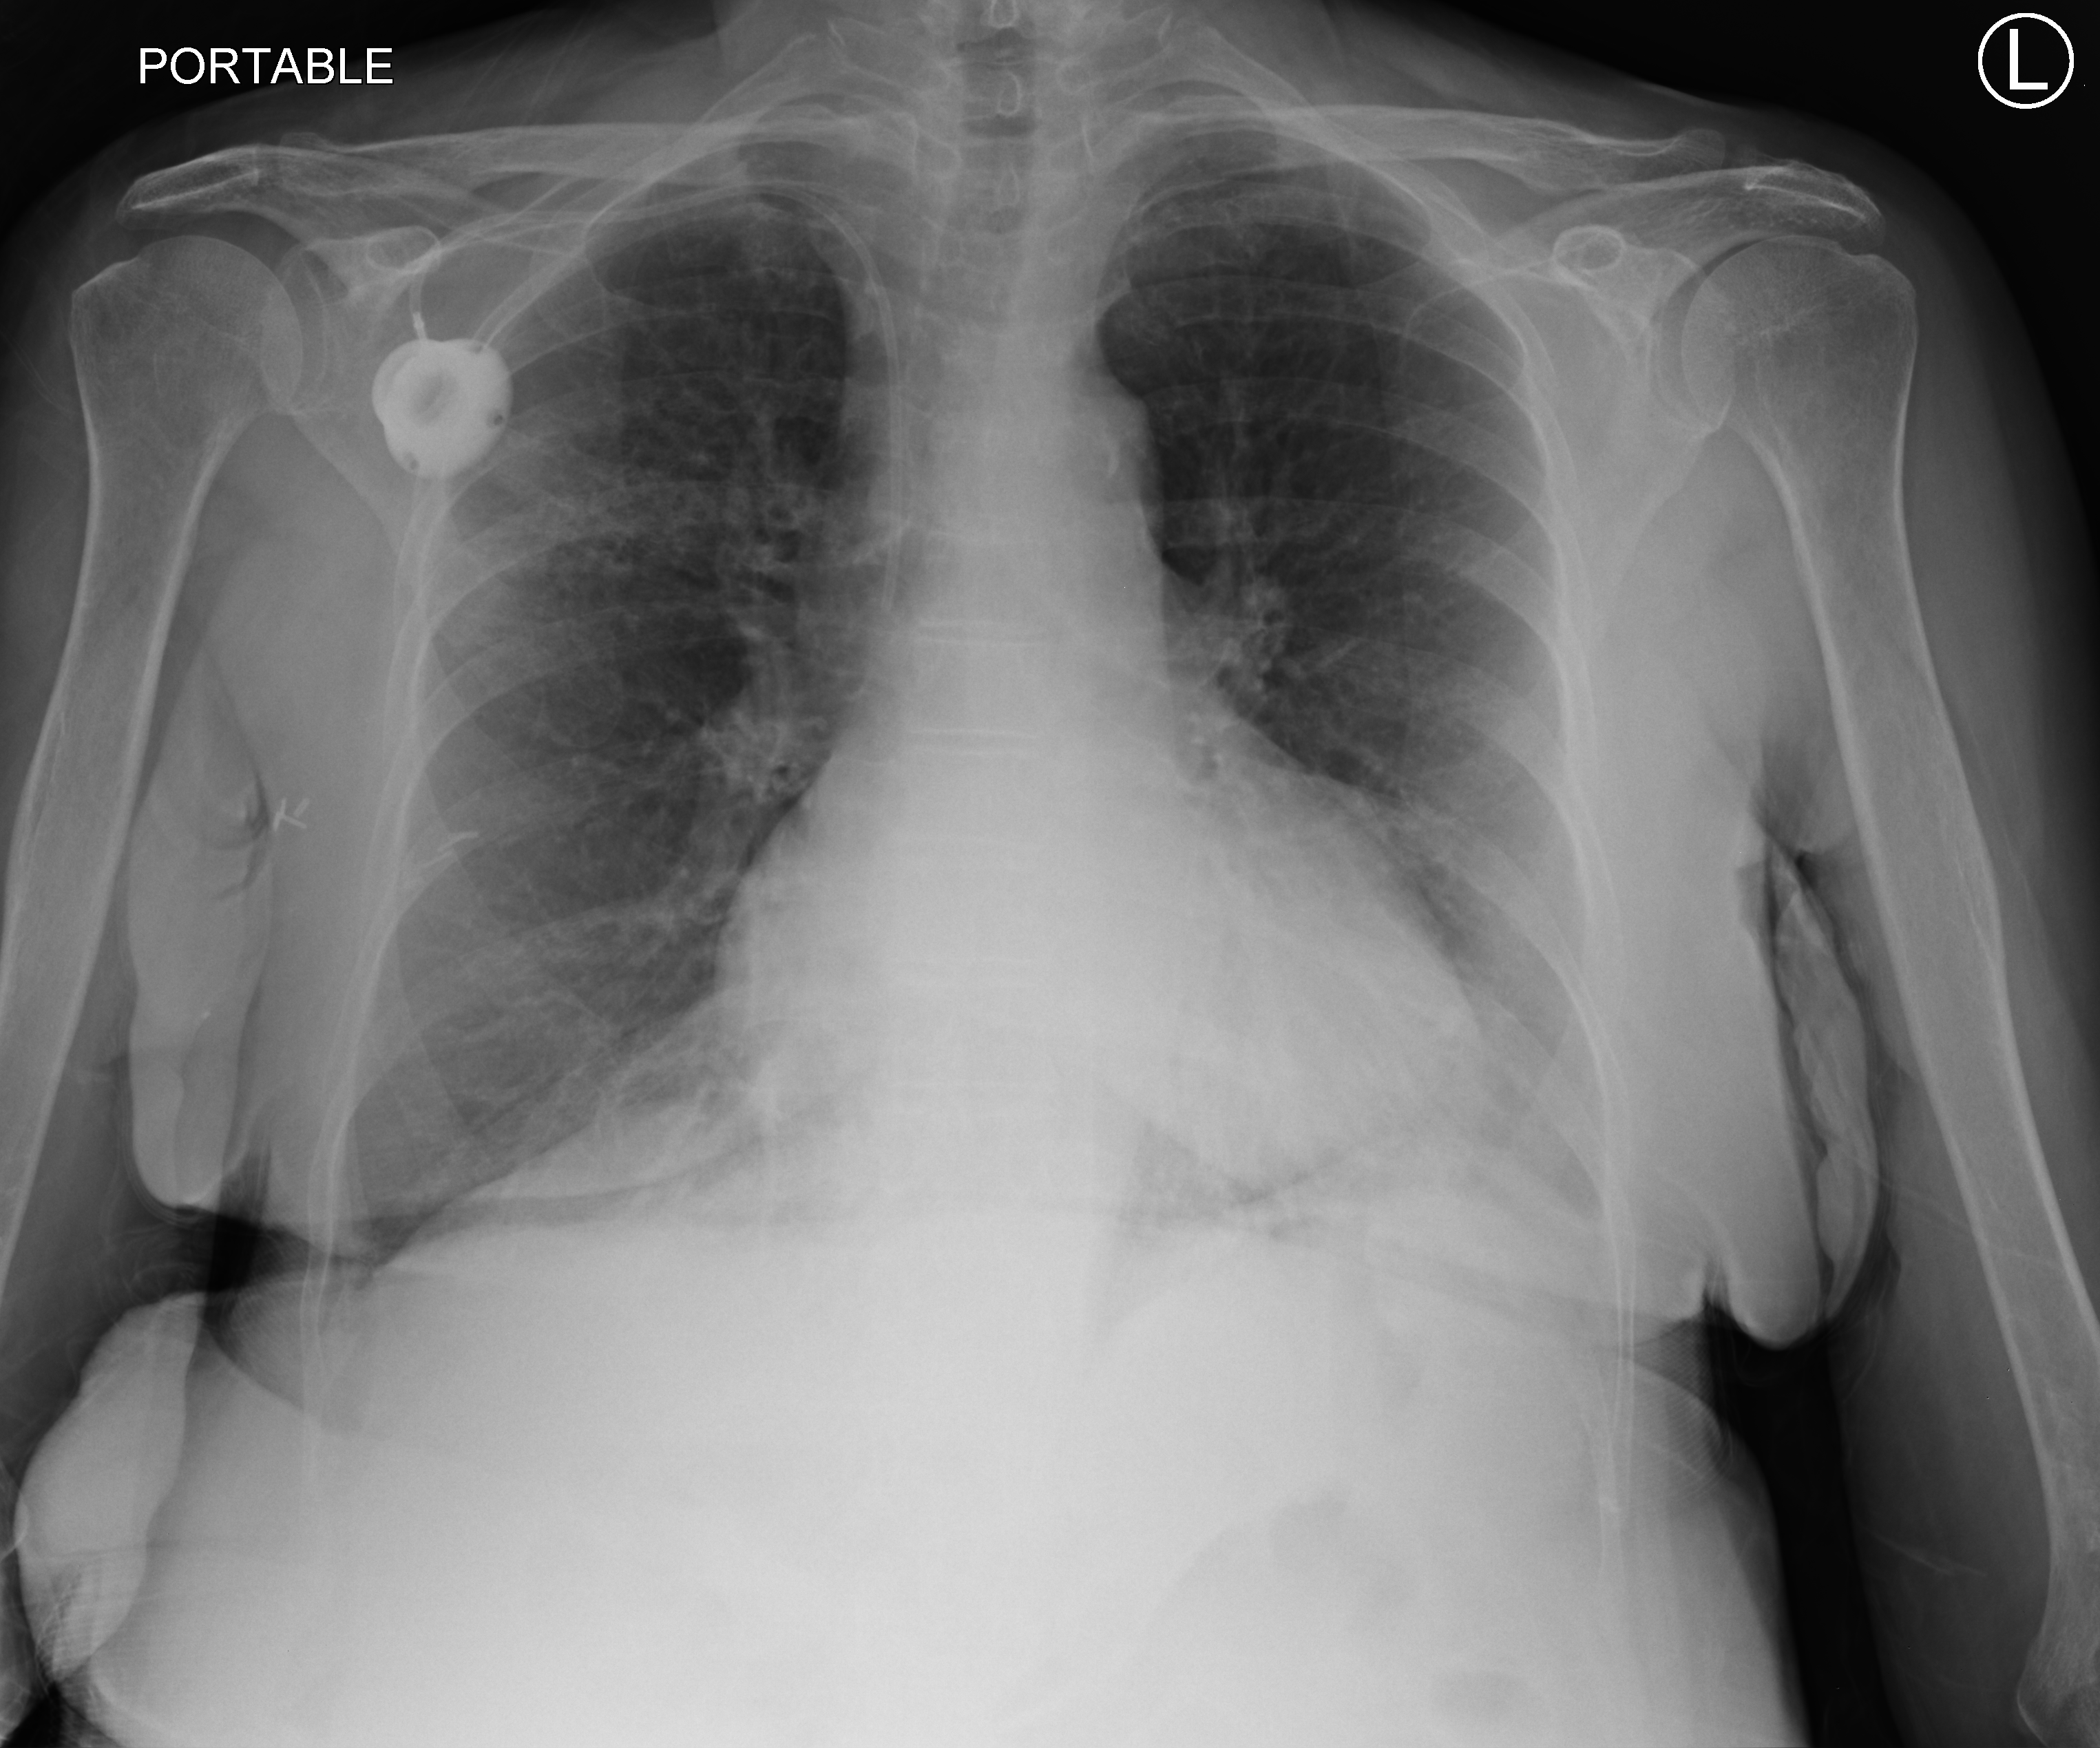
Frontal chest film.
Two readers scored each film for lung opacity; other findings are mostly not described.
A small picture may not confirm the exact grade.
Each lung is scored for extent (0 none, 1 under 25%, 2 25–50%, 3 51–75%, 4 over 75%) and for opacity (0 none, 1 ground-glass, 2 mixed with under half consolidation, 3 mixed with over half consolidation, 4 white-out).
Reader 1: extent right 1, left 1 (total 2); opacity right 1, left 2 (total 3).
Reader 2: extent right 1, left 1 (total 2); opacity right 1, left 1 (total 2).